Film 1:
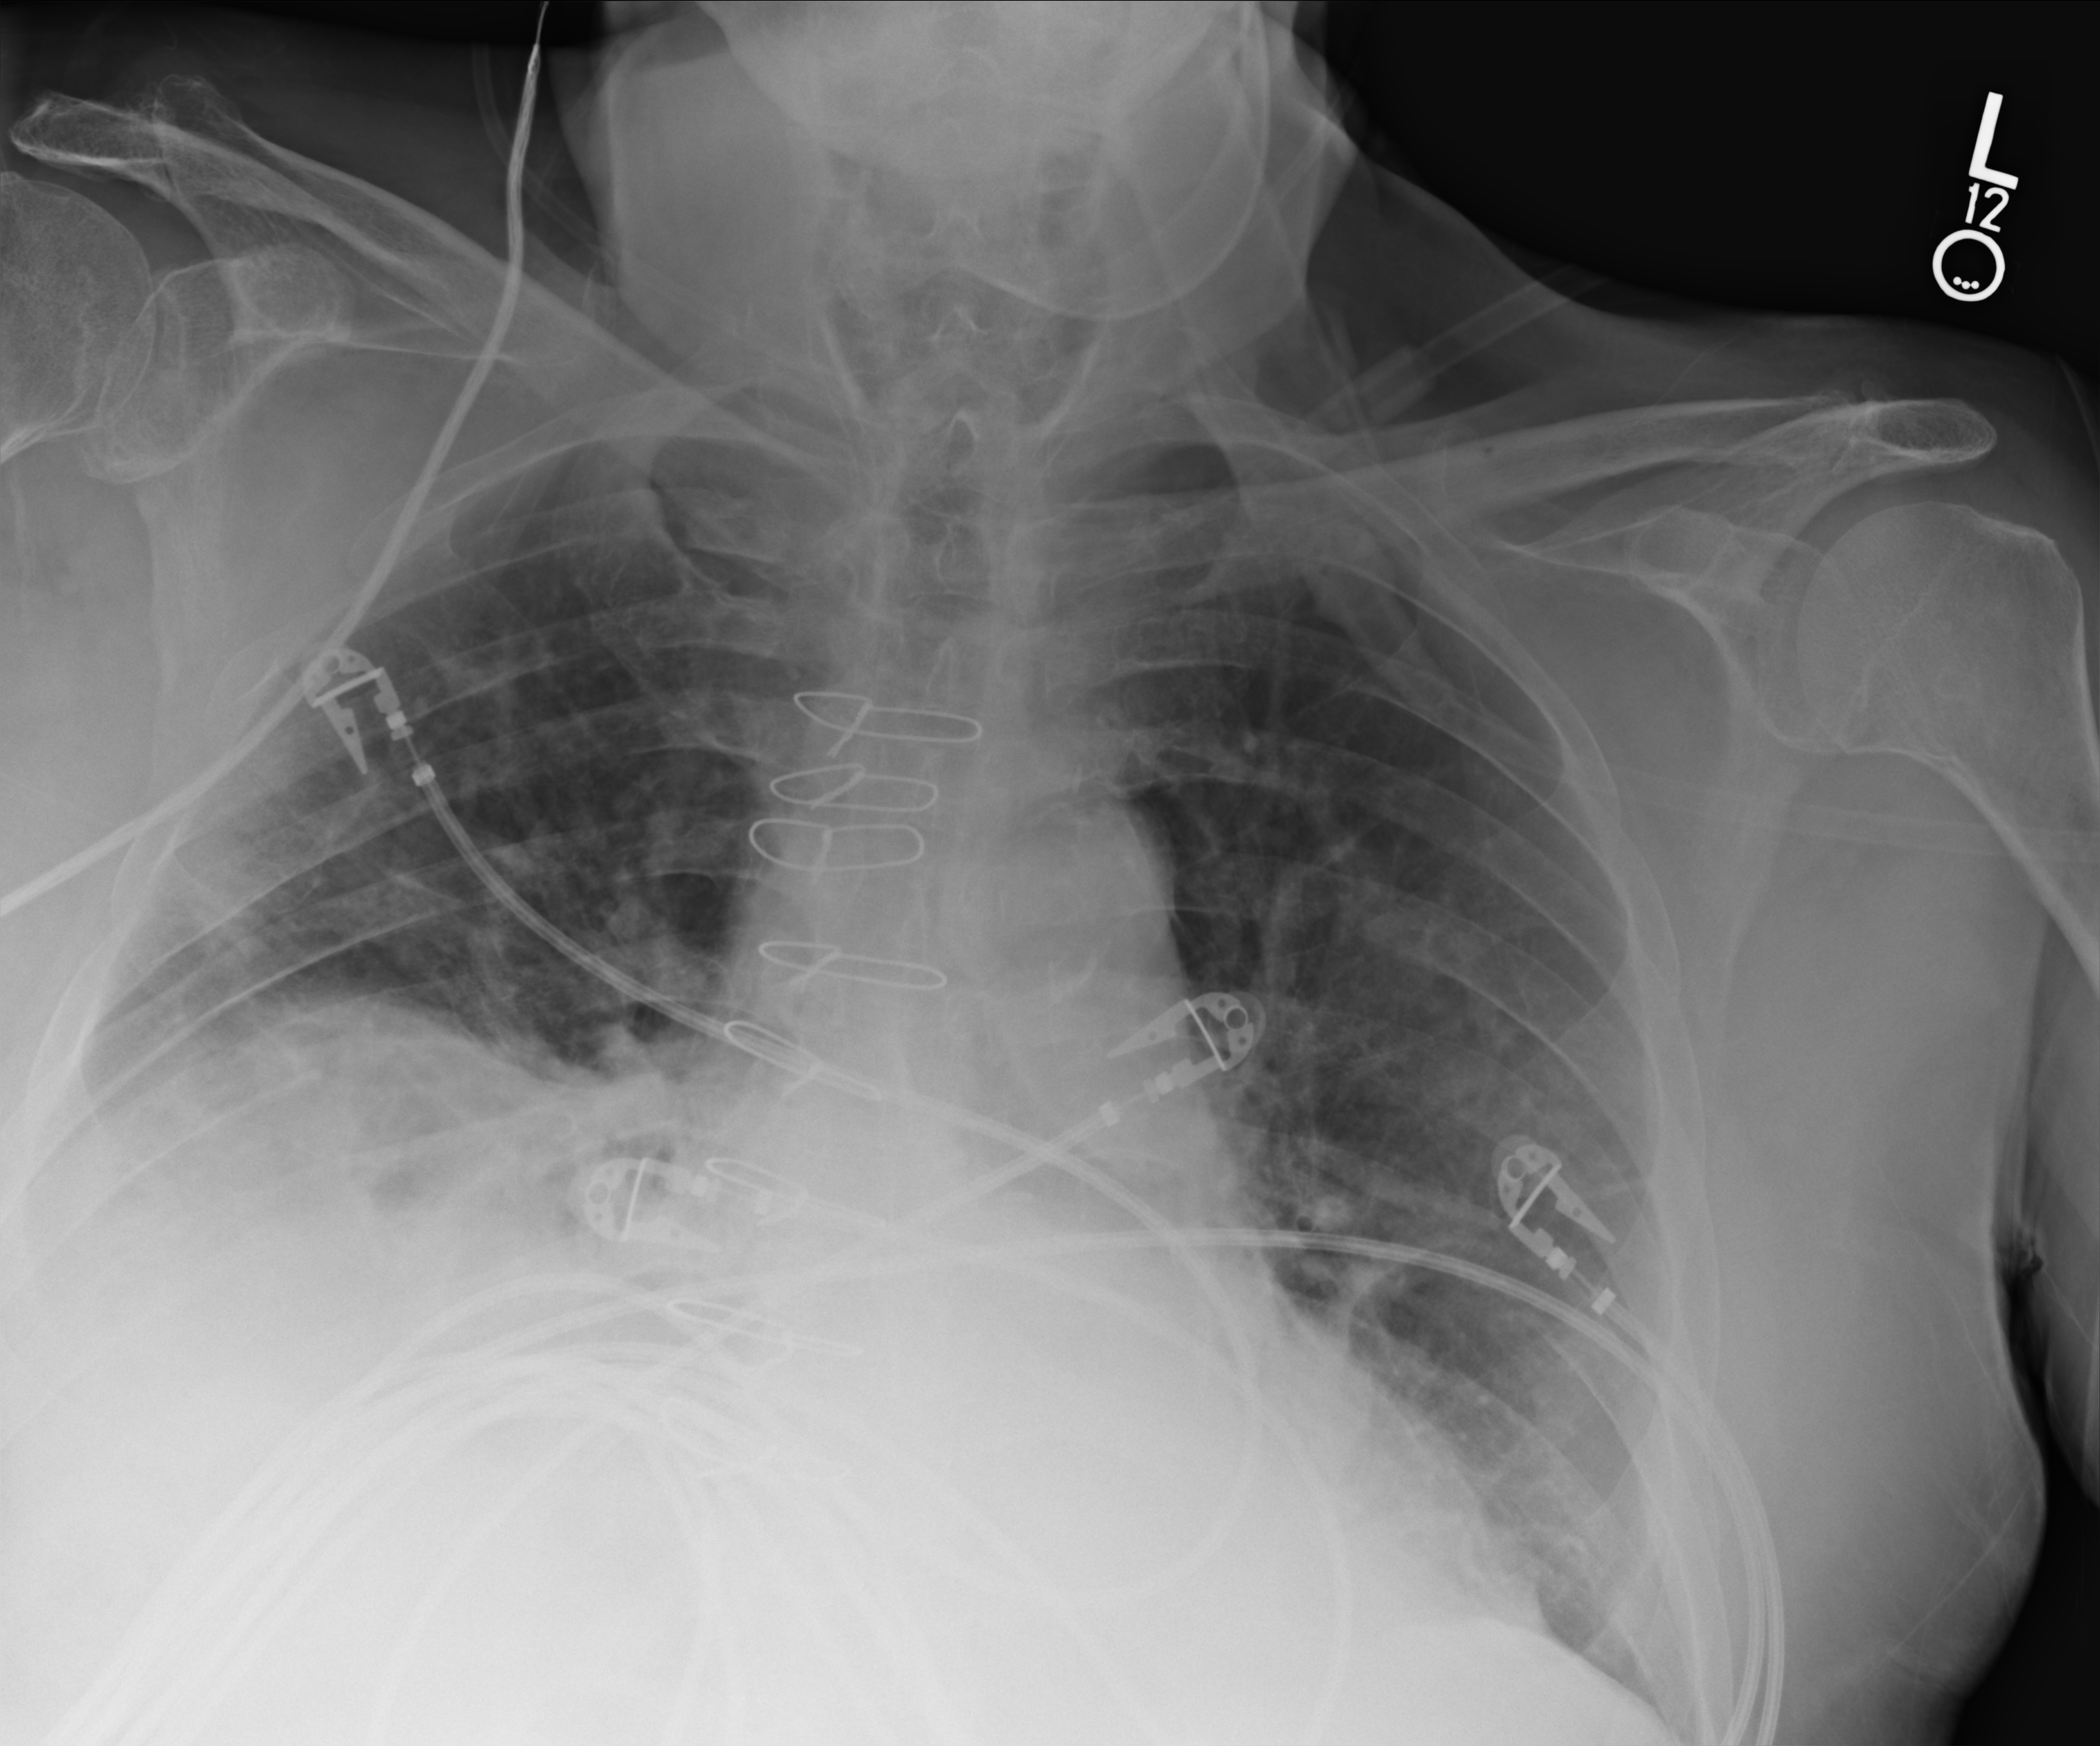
Chest X-ray, frontal view.
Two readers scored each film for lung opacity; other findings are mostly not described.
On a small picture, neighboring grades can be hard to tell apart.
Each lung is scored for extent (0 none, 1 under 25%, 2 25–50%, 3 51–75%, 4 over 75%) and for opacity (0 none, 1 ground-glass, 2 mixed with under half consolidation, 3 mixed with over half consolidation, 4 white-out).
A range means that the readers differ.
Right lung extent 1, opacity 1; left lung extent 2–3, opacity 1. Mean totals: extent 3.5 of 8, opacity 2 of 8.
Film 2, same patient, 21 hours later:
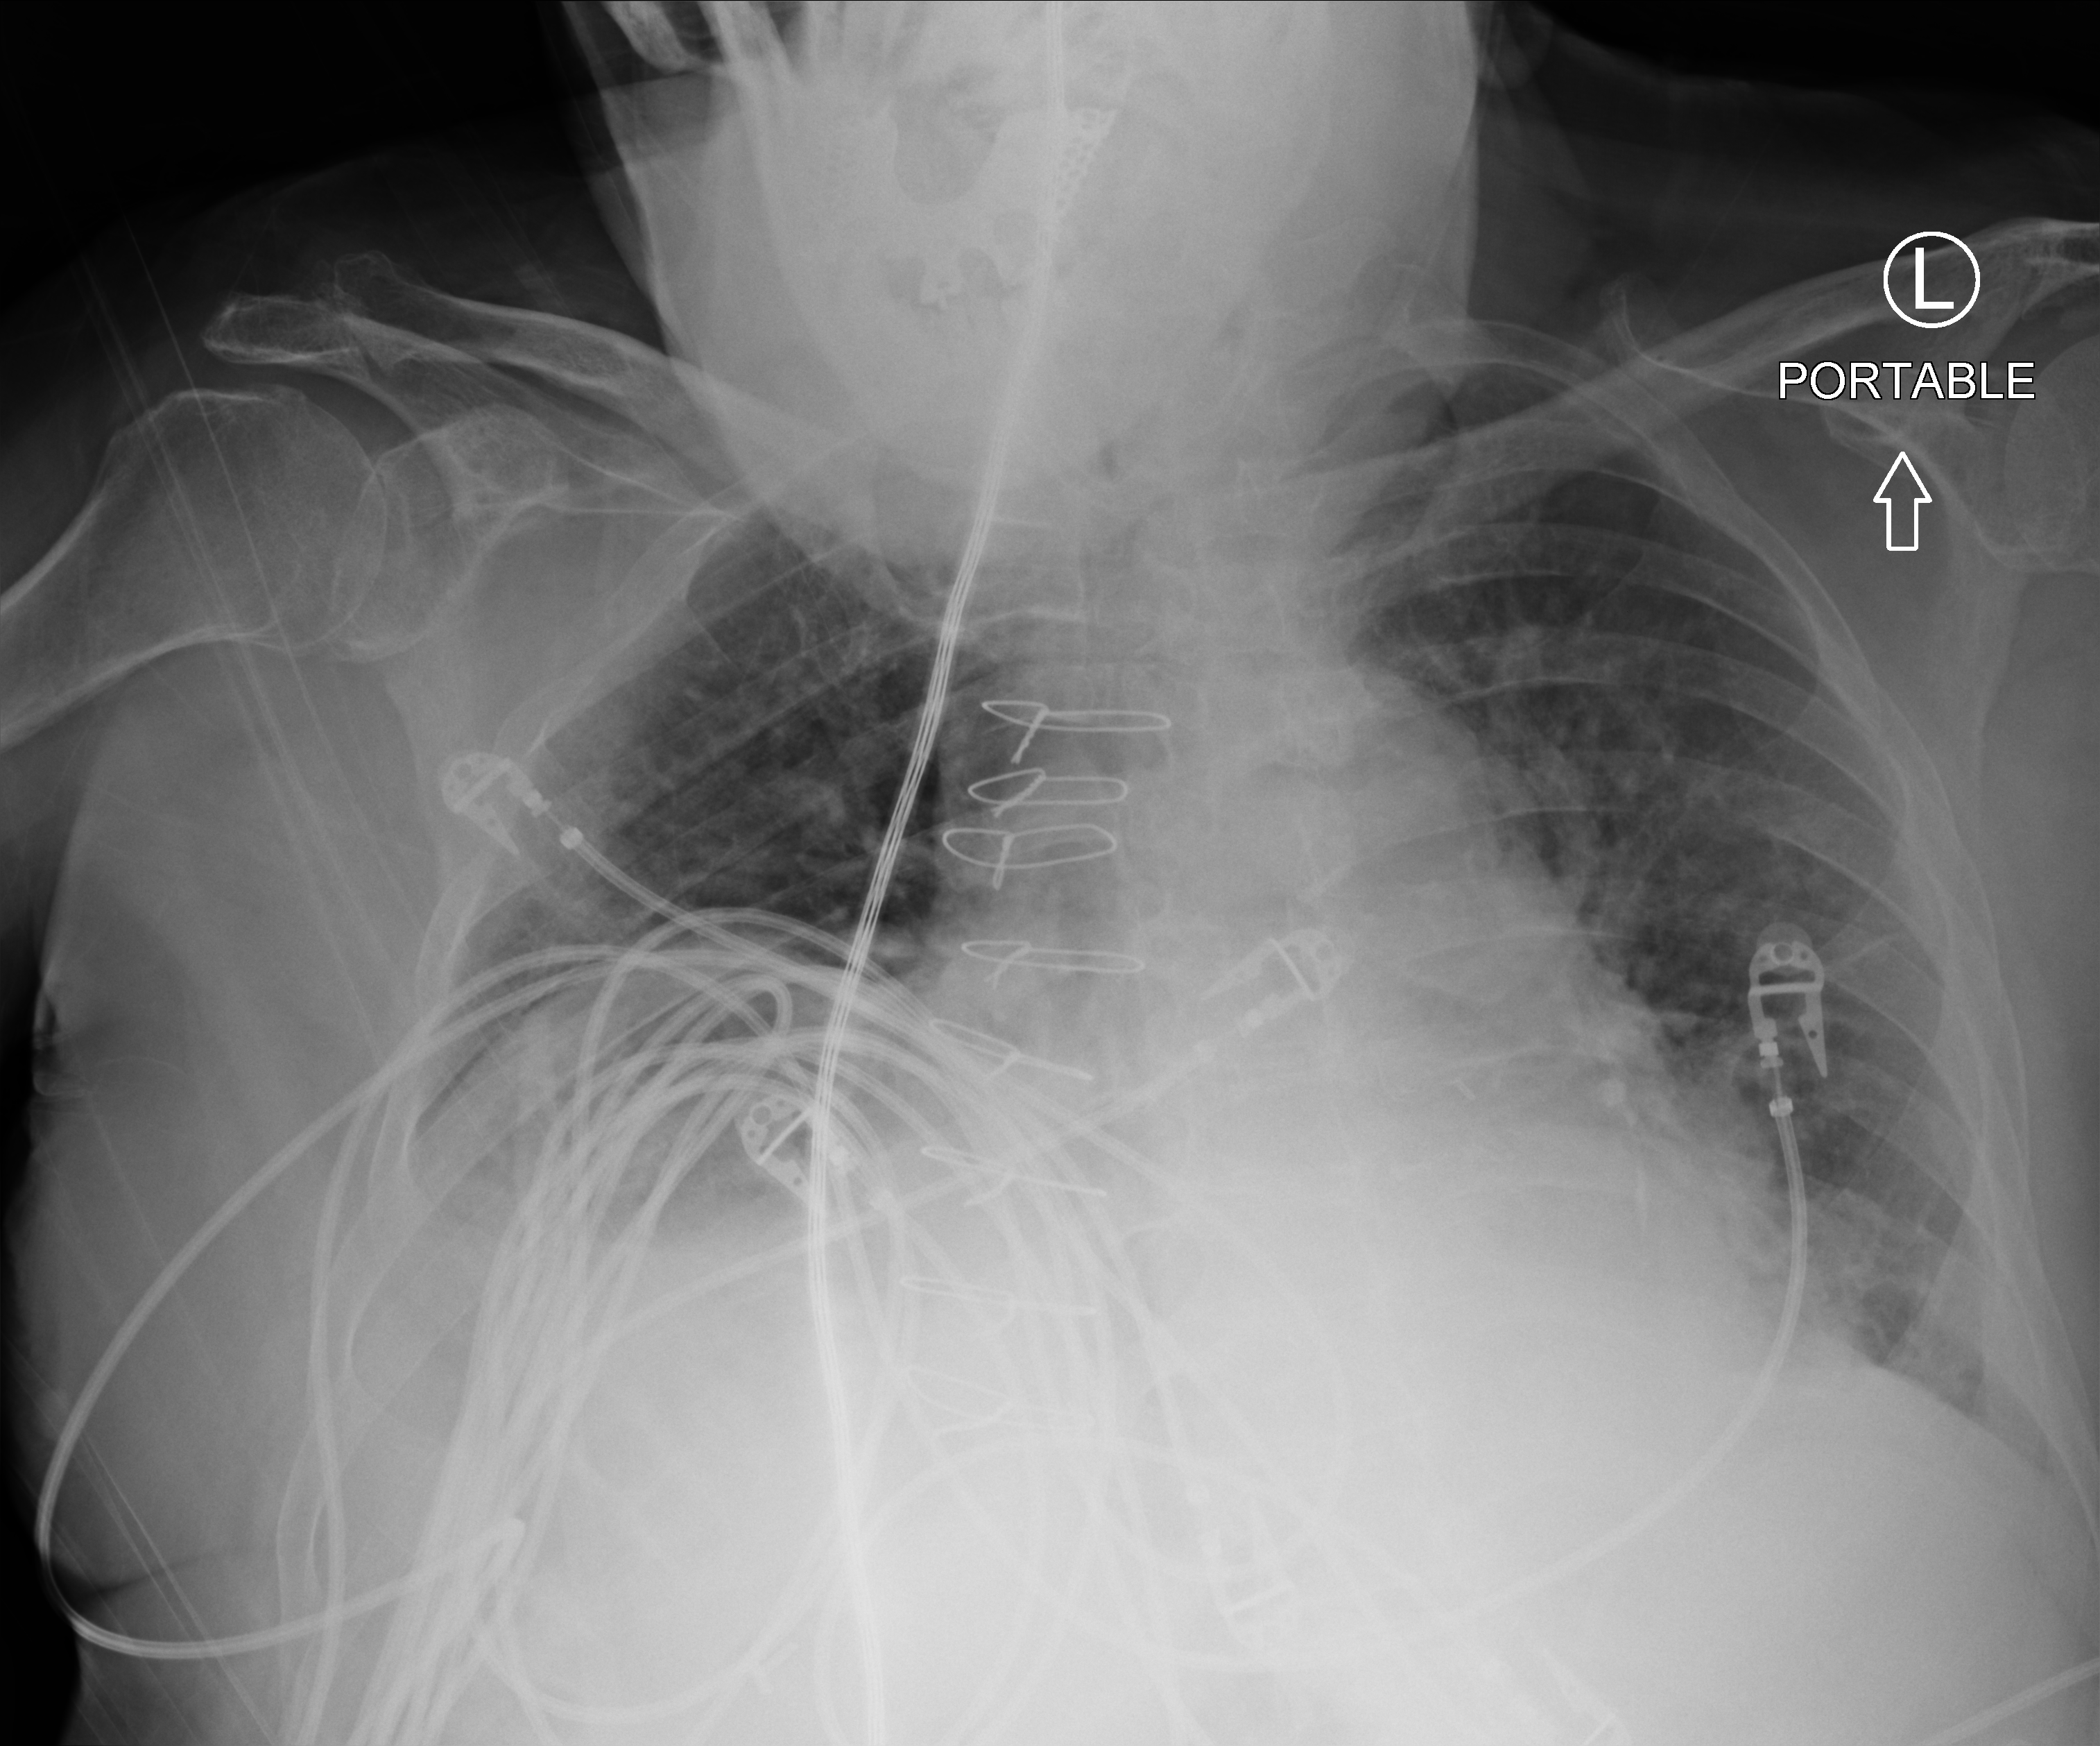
Right lung extent 2, opacity 2; left lung extent 3, opacity 2. Mean totals: extent 5 of 8, opacity 4 of 8.
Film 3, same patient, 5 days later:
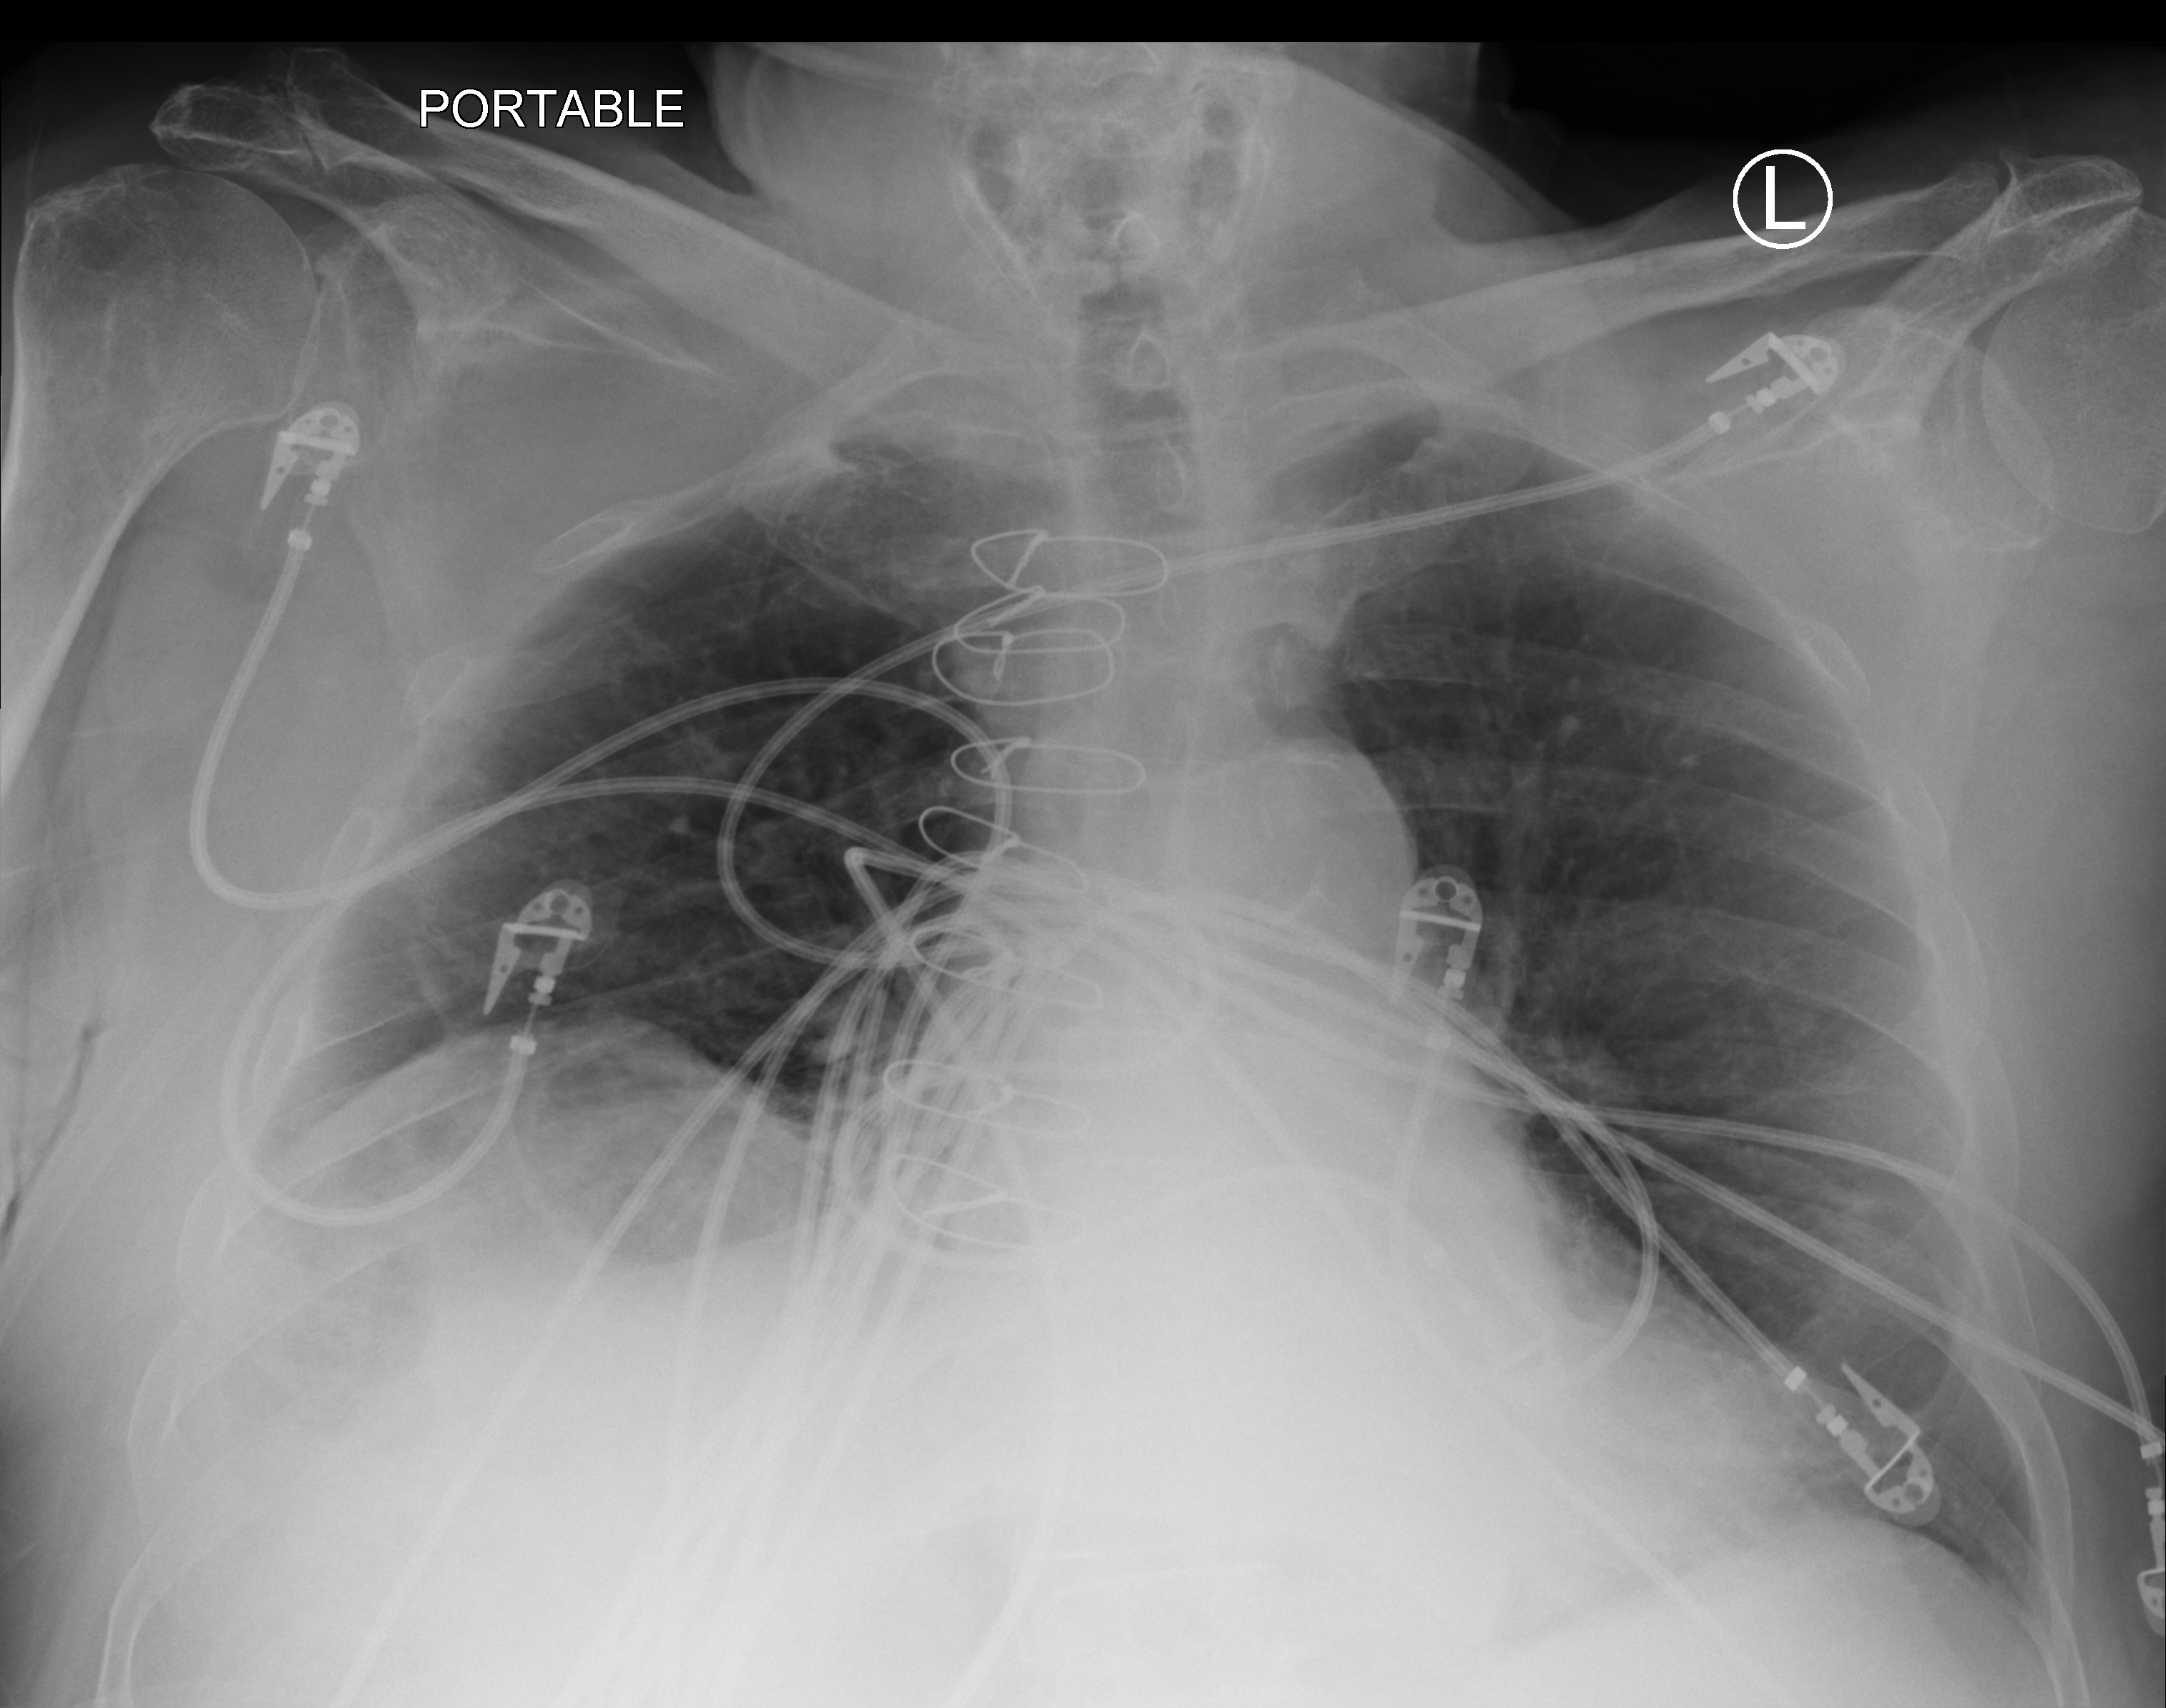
Right lung extent 0, opacity 0; left lung extent 0–2, opacity 0–1. Mean totals: extent 1 of 8, opacity 0.5 of 8.
Mean total extent fell from 3.5 of 8 on the first film to 1 on the last.